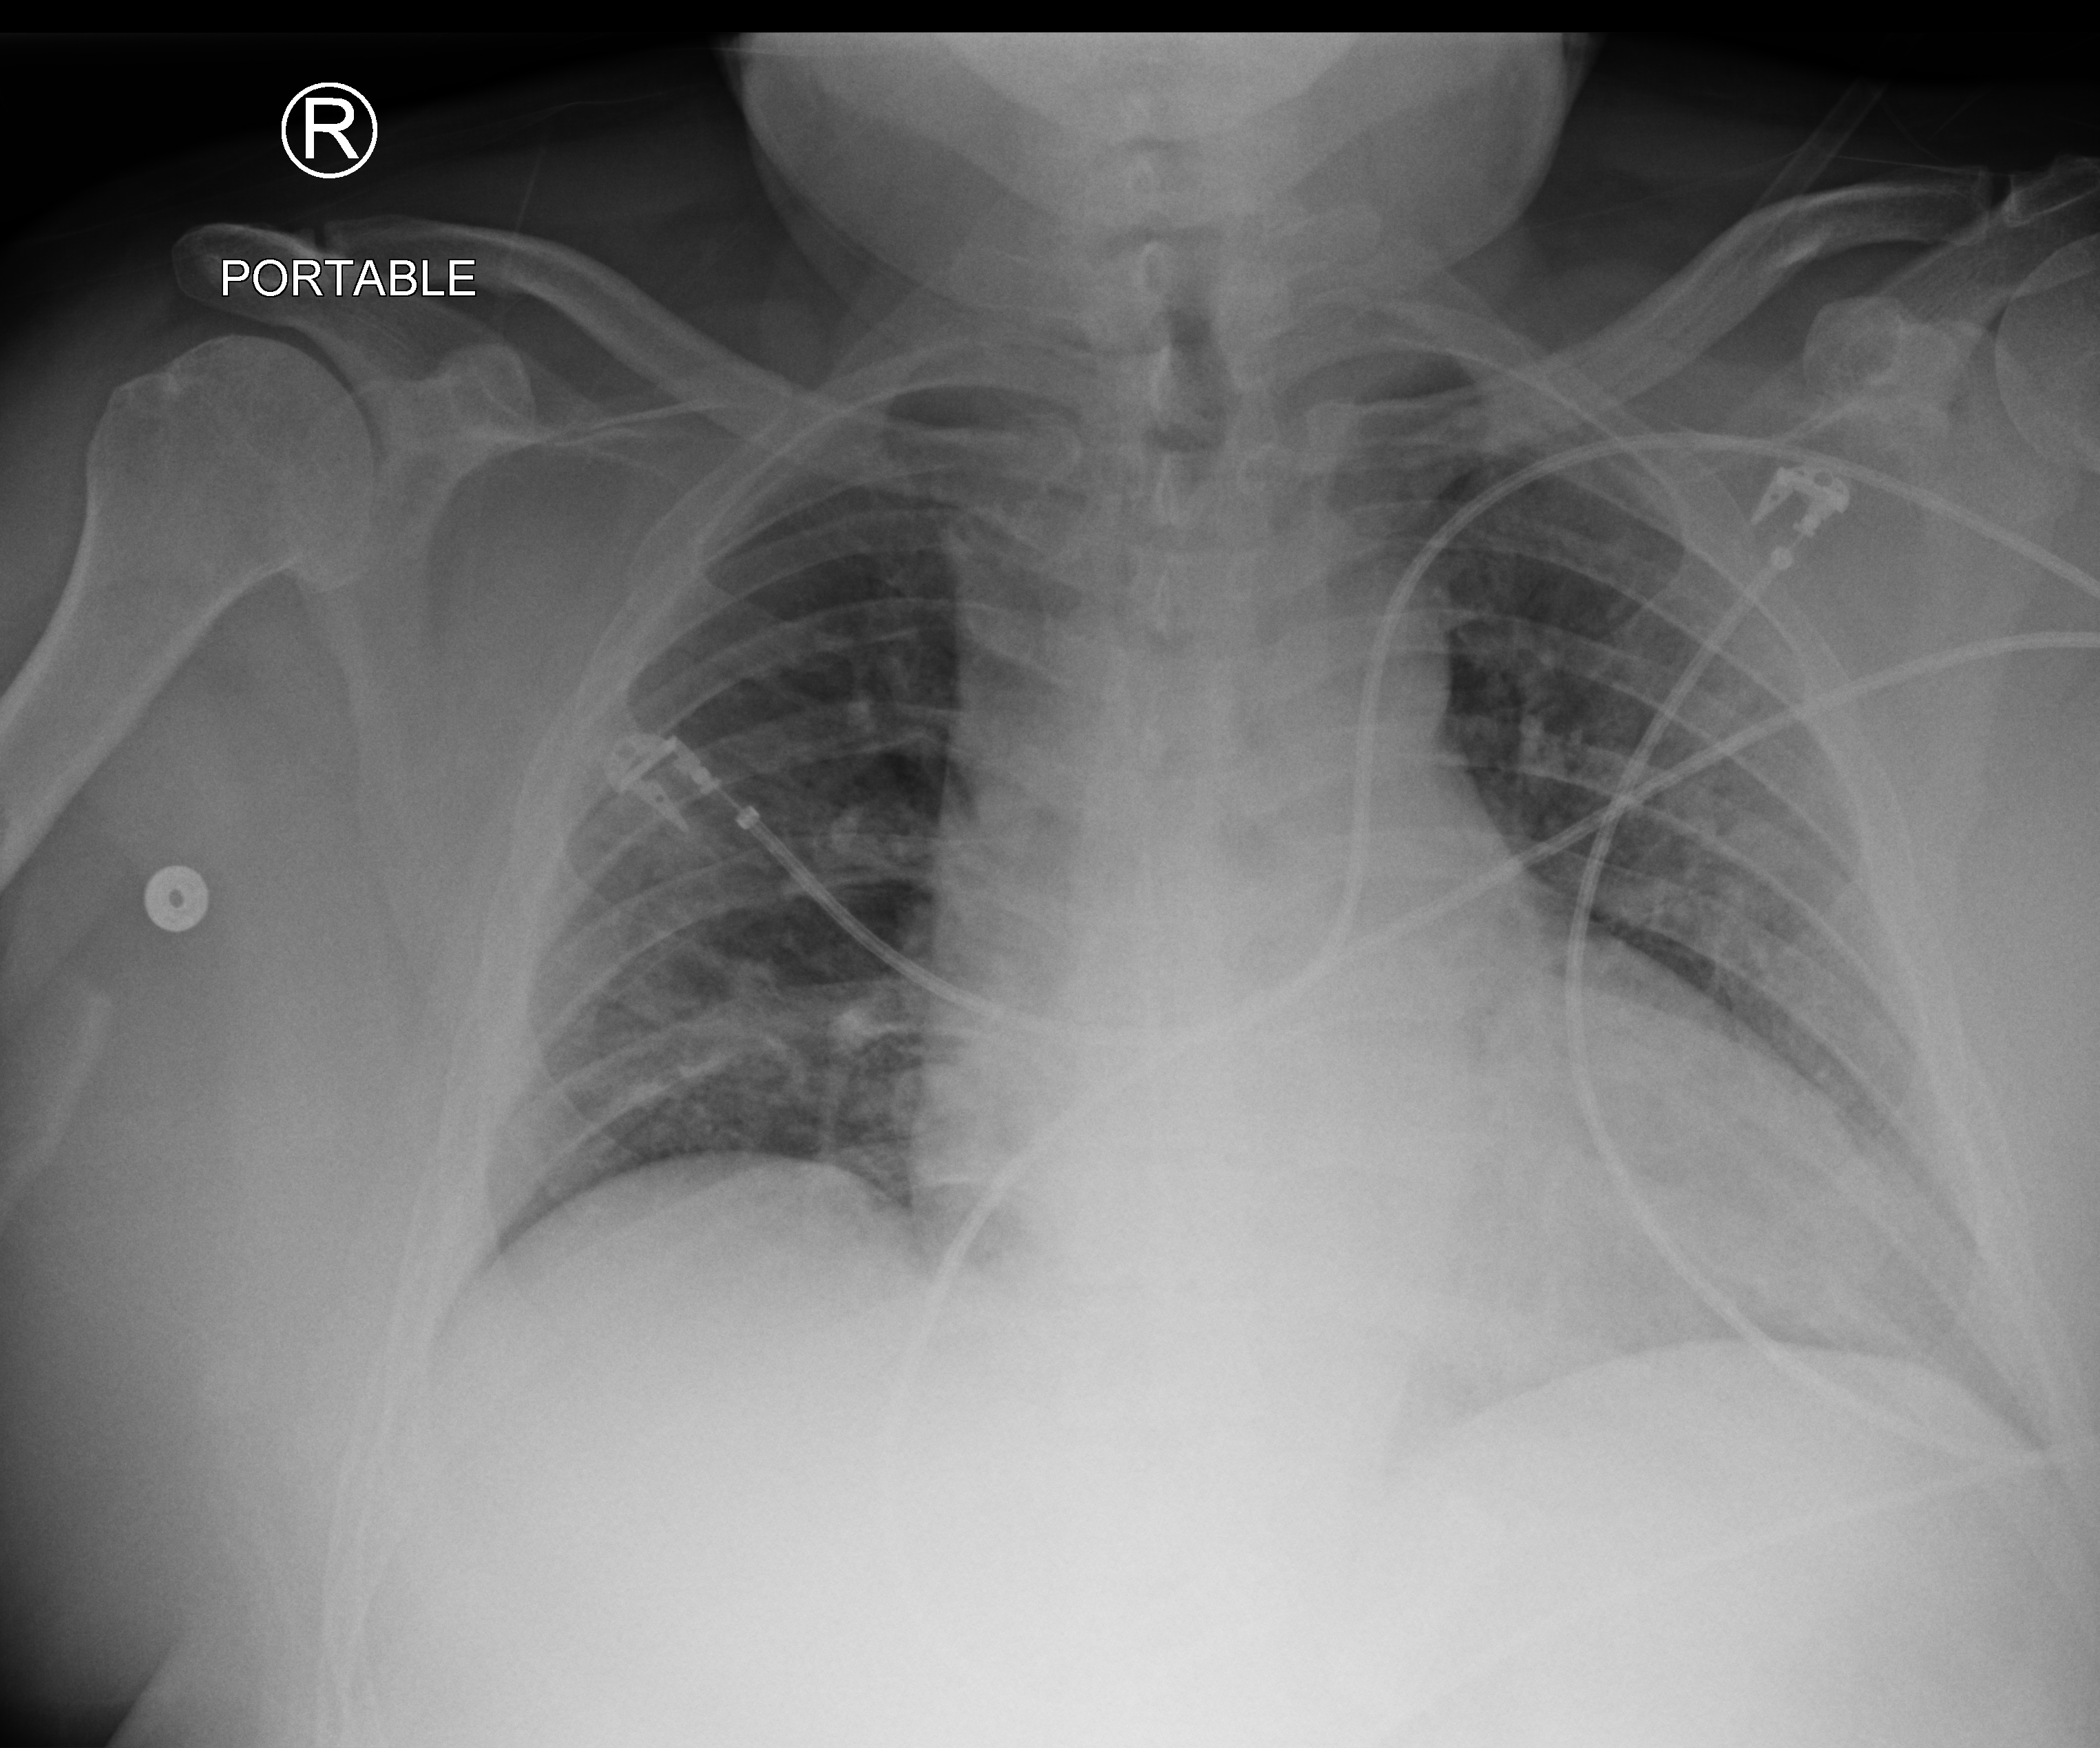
Frontal chest film.
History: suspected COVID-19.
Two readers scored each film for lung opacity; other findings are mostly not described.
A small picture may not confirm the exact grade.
Right lung: one reader saw ground-glass opacity, involving 25–50%; the other saw mixed opacity, mostly ground-glass, involving 25–50%. Left lung: one reader saw ground-glass opacity, involving 25–50%; the other saw mixed opacity, mostly ground-glass, involving under 25%.